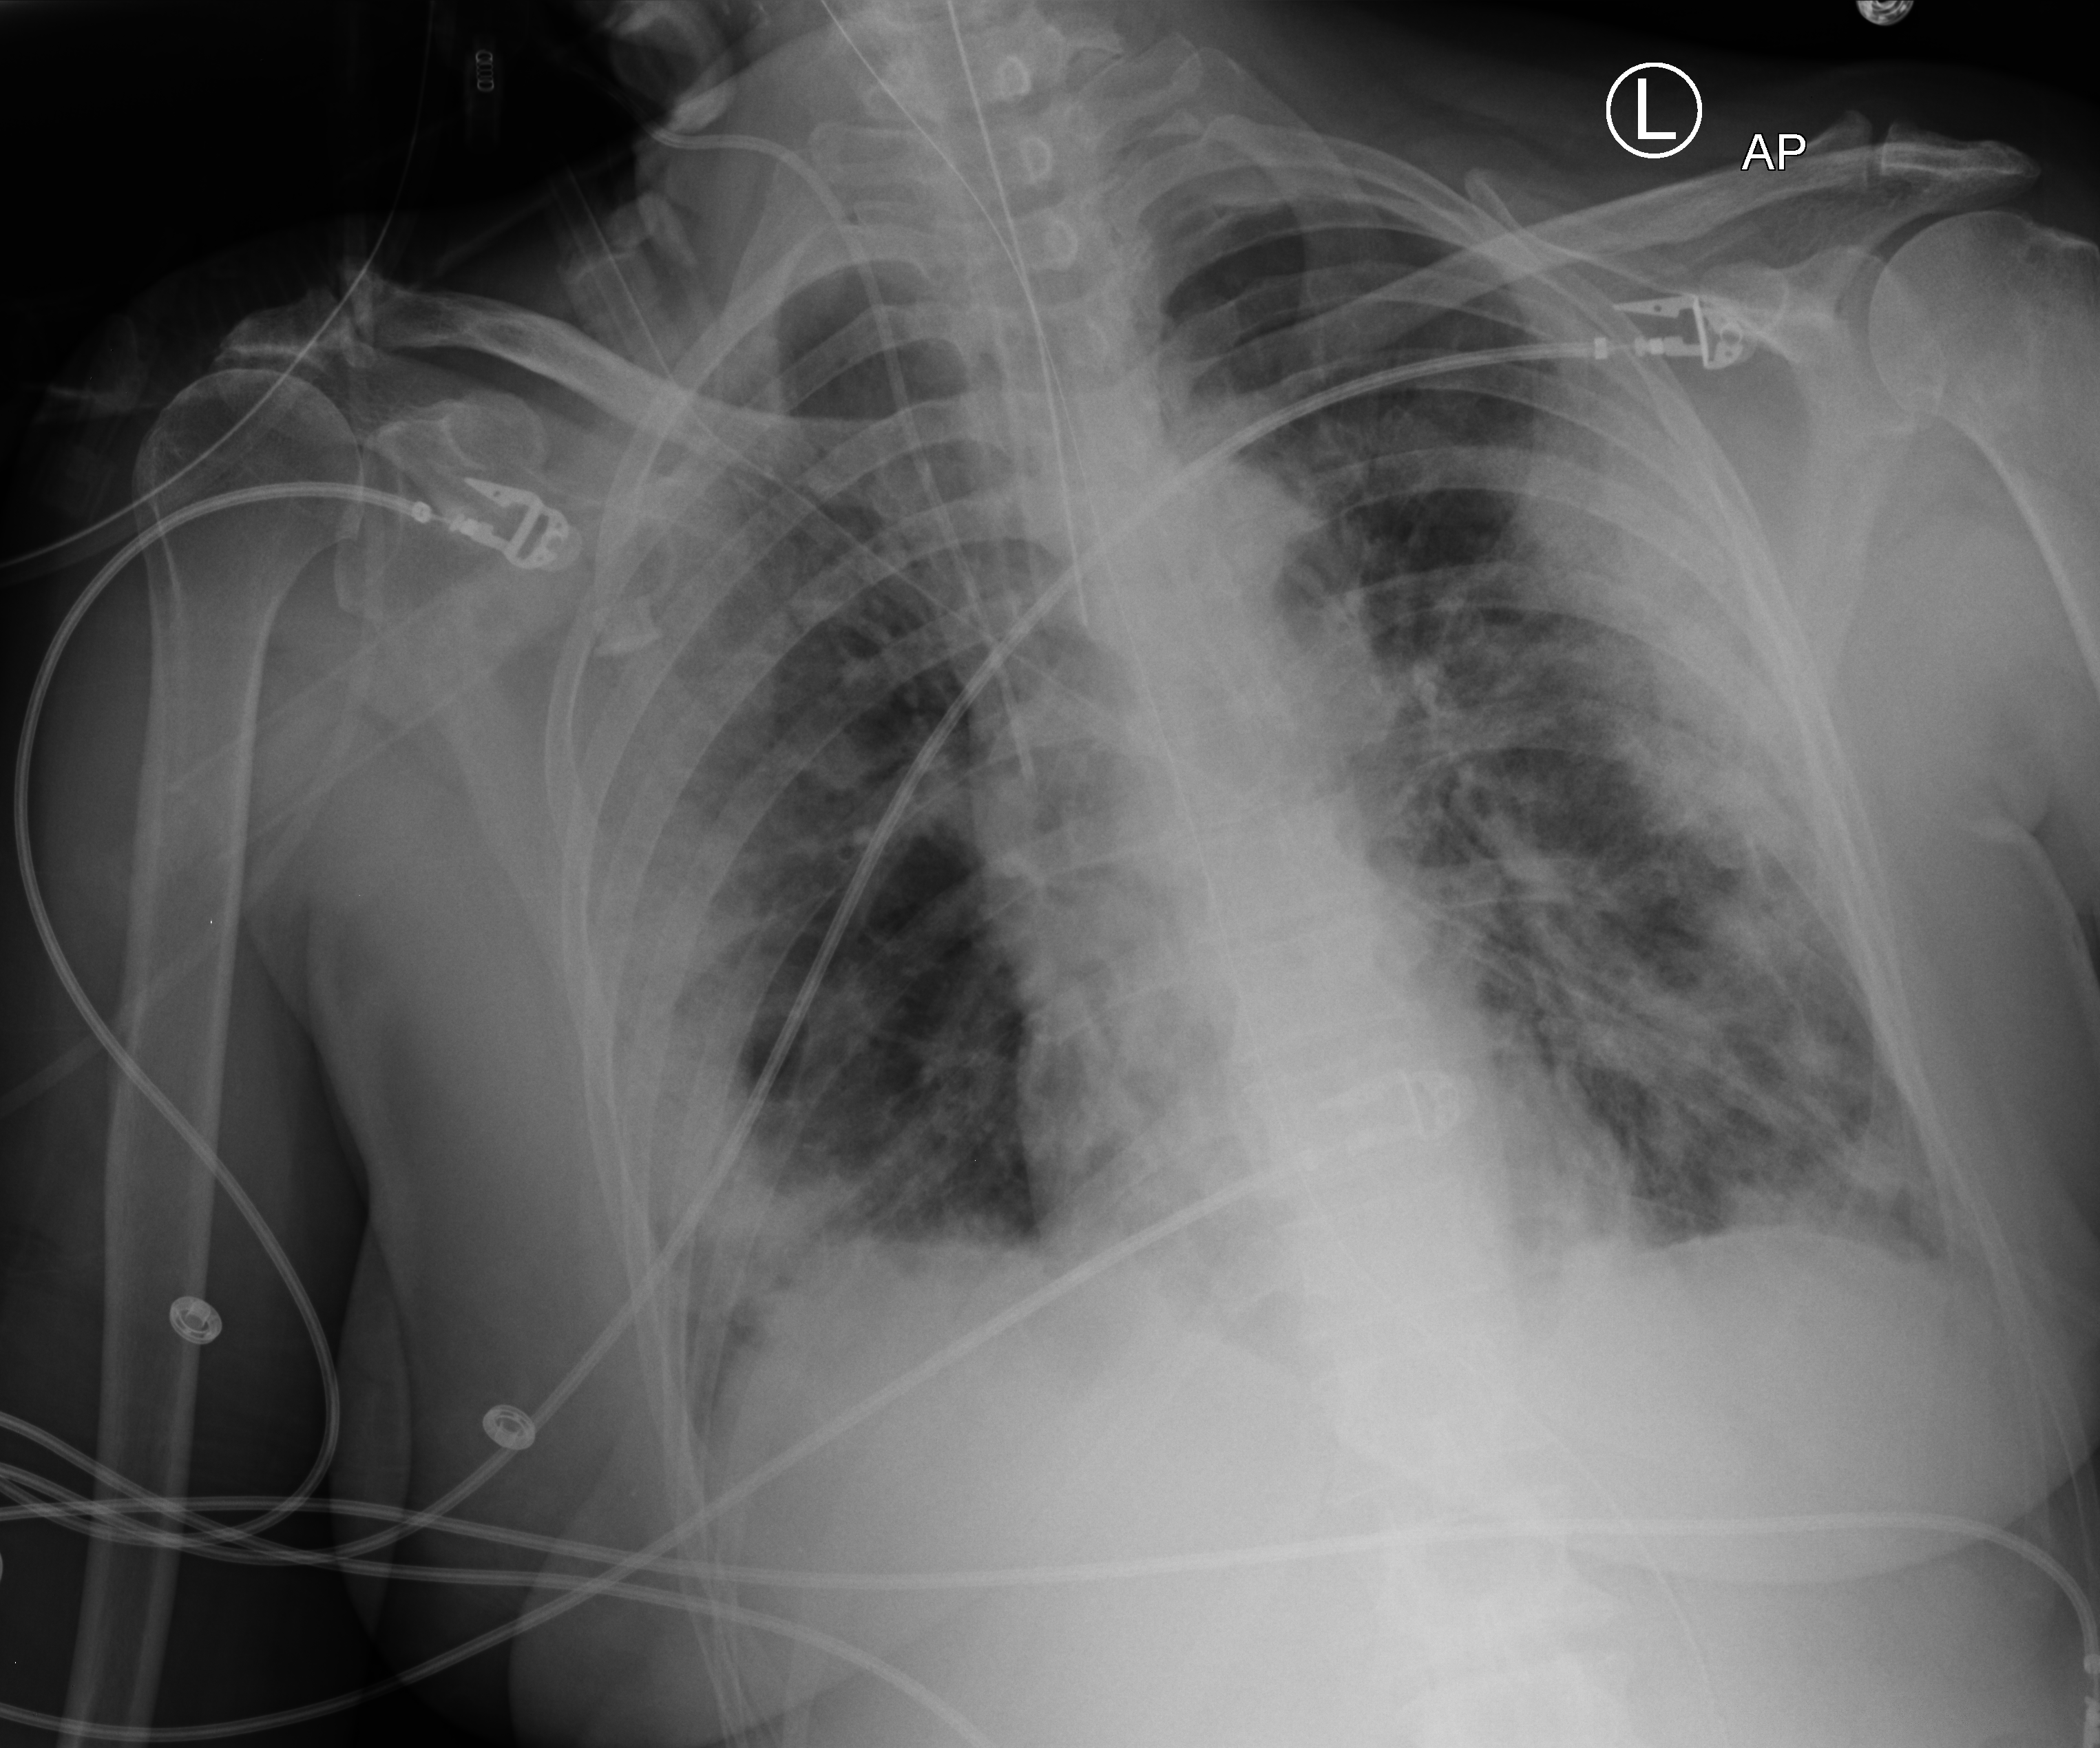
Chest X-ray, frontal view.
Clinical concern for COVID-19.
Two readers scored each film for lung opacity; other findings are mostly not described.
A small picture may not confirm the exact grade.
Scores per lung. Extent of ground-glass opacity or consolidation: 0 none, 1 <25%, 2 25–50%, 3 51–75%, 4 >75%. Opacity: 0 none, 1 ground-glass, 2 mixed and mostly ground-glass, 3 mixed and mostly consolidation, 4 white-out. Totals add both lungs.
{"reads": [{"right_extent": 3, "right_opacity": 3, "left_extent": 3, "left_opacity": 3}, {"right_extent": 4, "right_opacity": 3, "left_extent": 3, "left_opacity": 2}]}